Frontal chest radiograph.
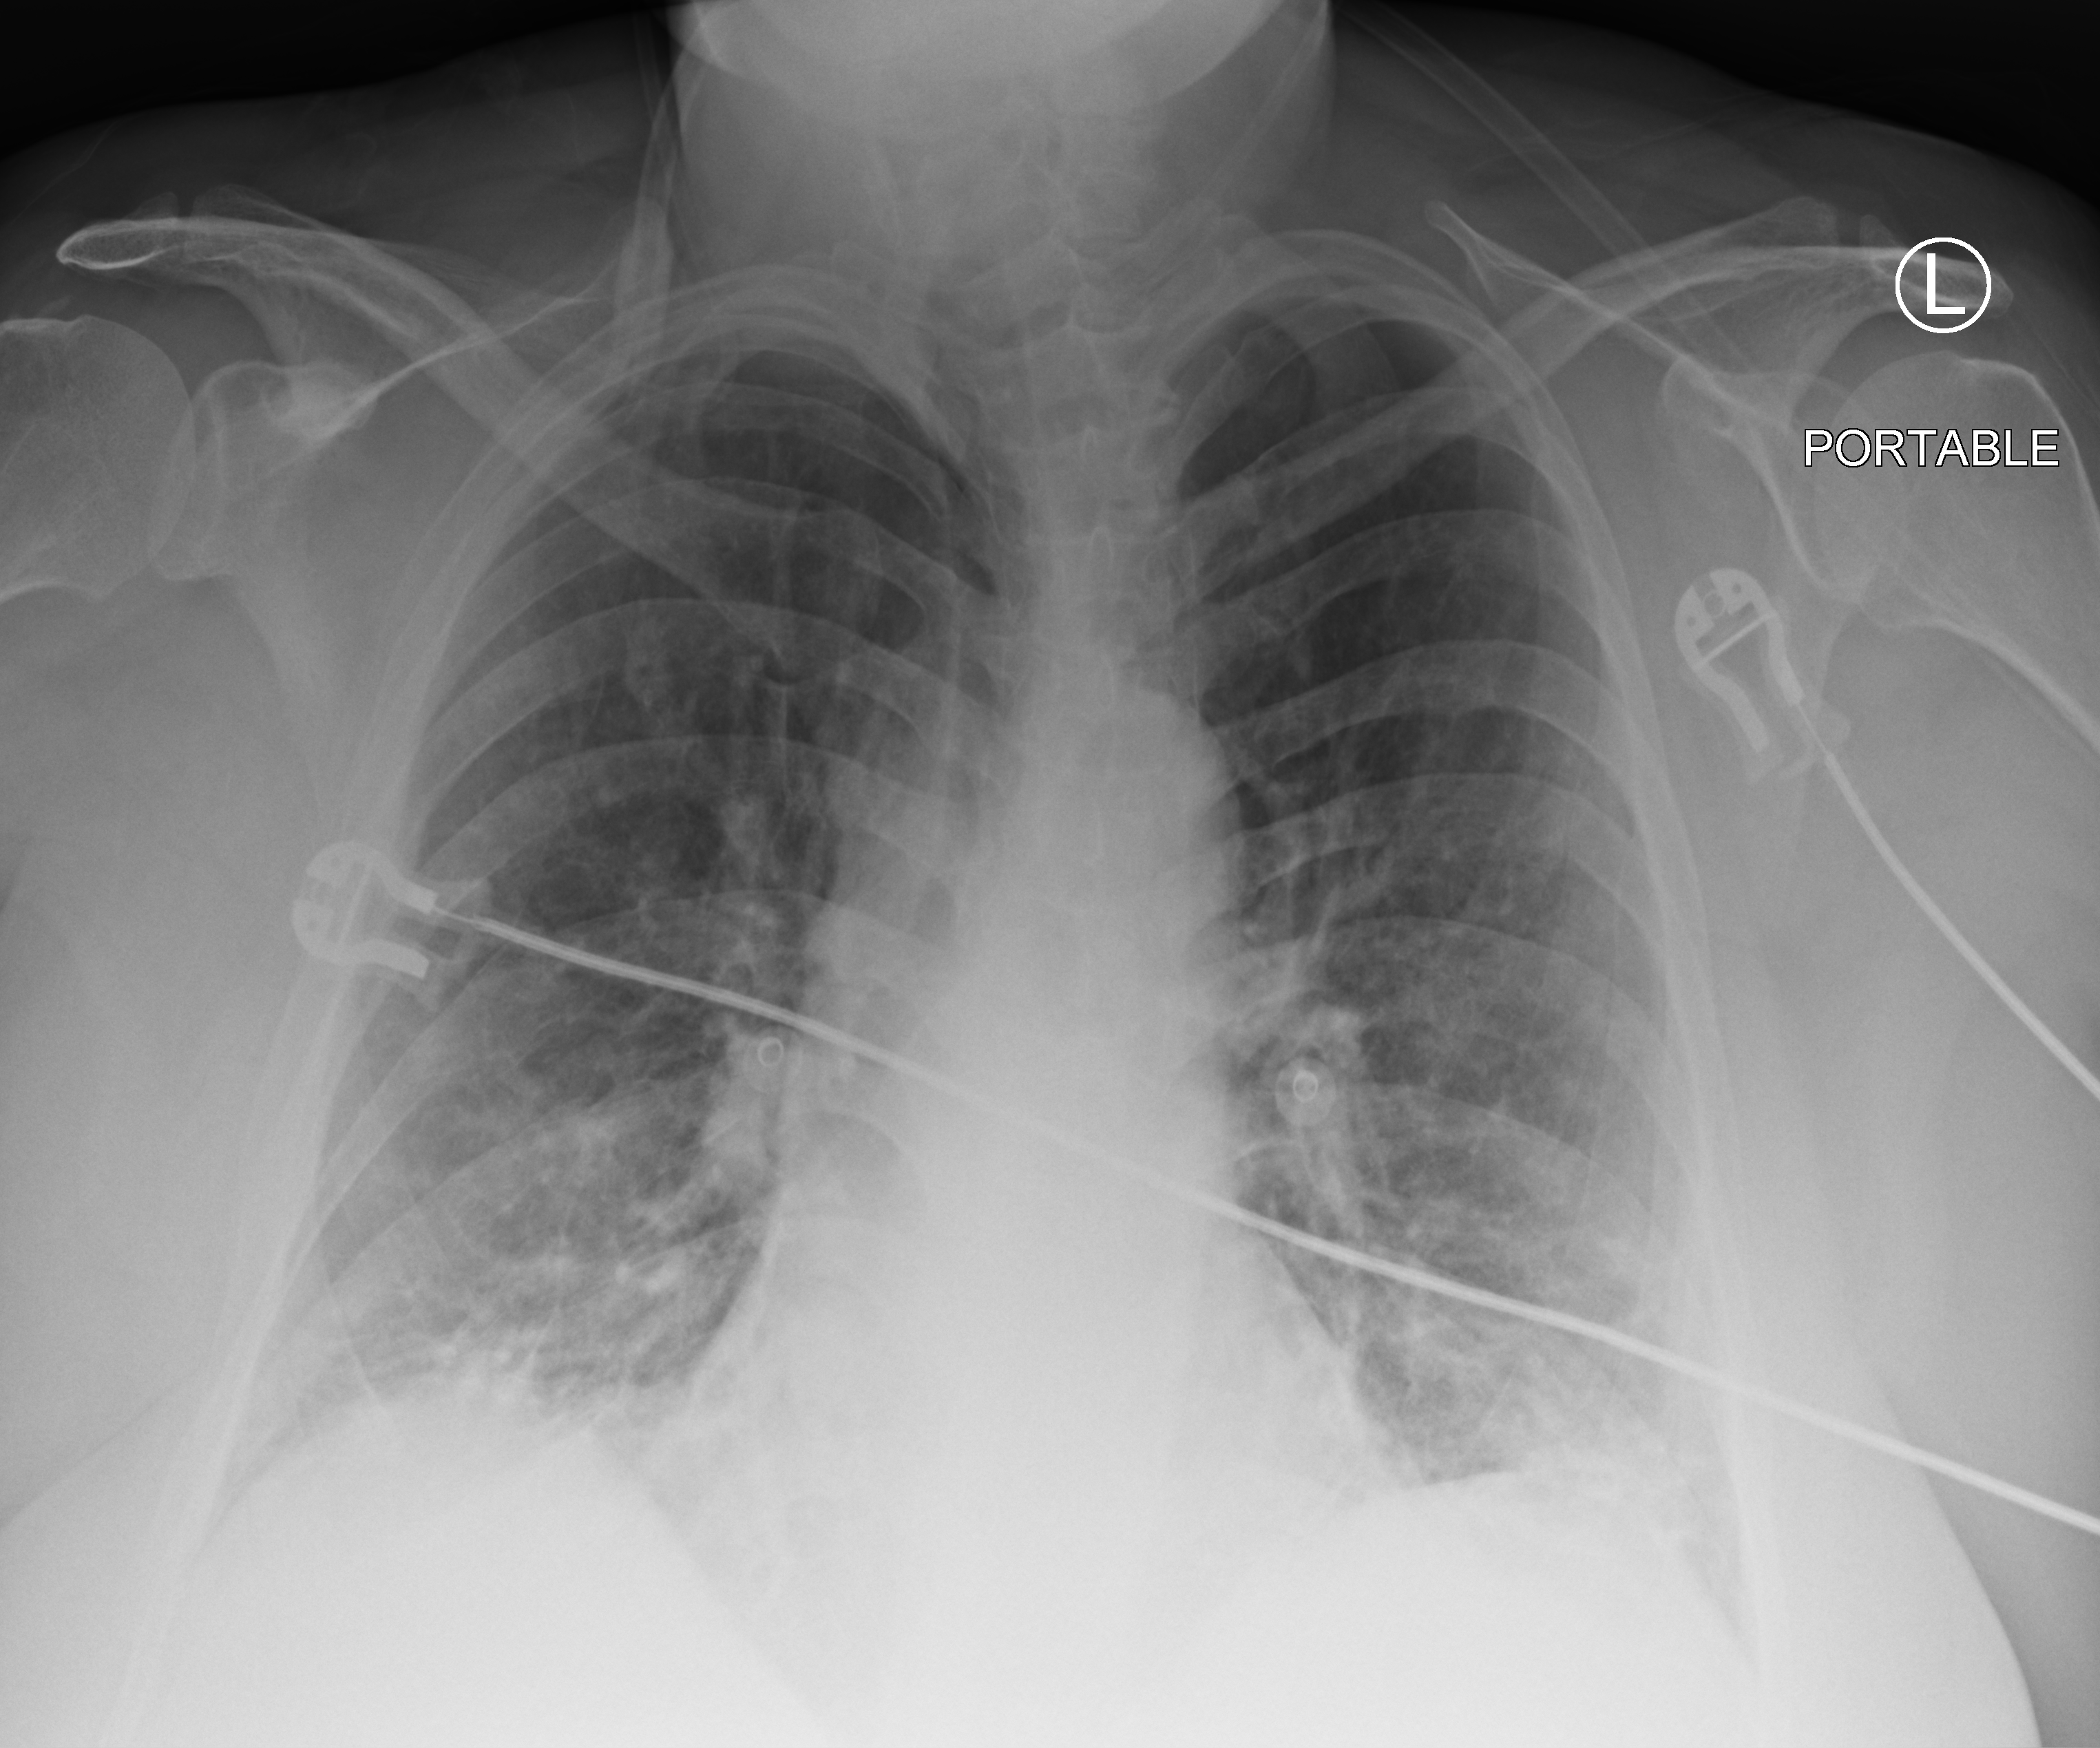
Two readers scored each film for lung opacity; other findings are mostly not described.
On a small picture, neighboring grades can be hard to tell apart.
Right lung: mixed opacity, mostly ground-glass, involving up to 50% (readers differ). Left lung: mixed opacity, mostly ground-glass, involving up to 50% (readers differ).